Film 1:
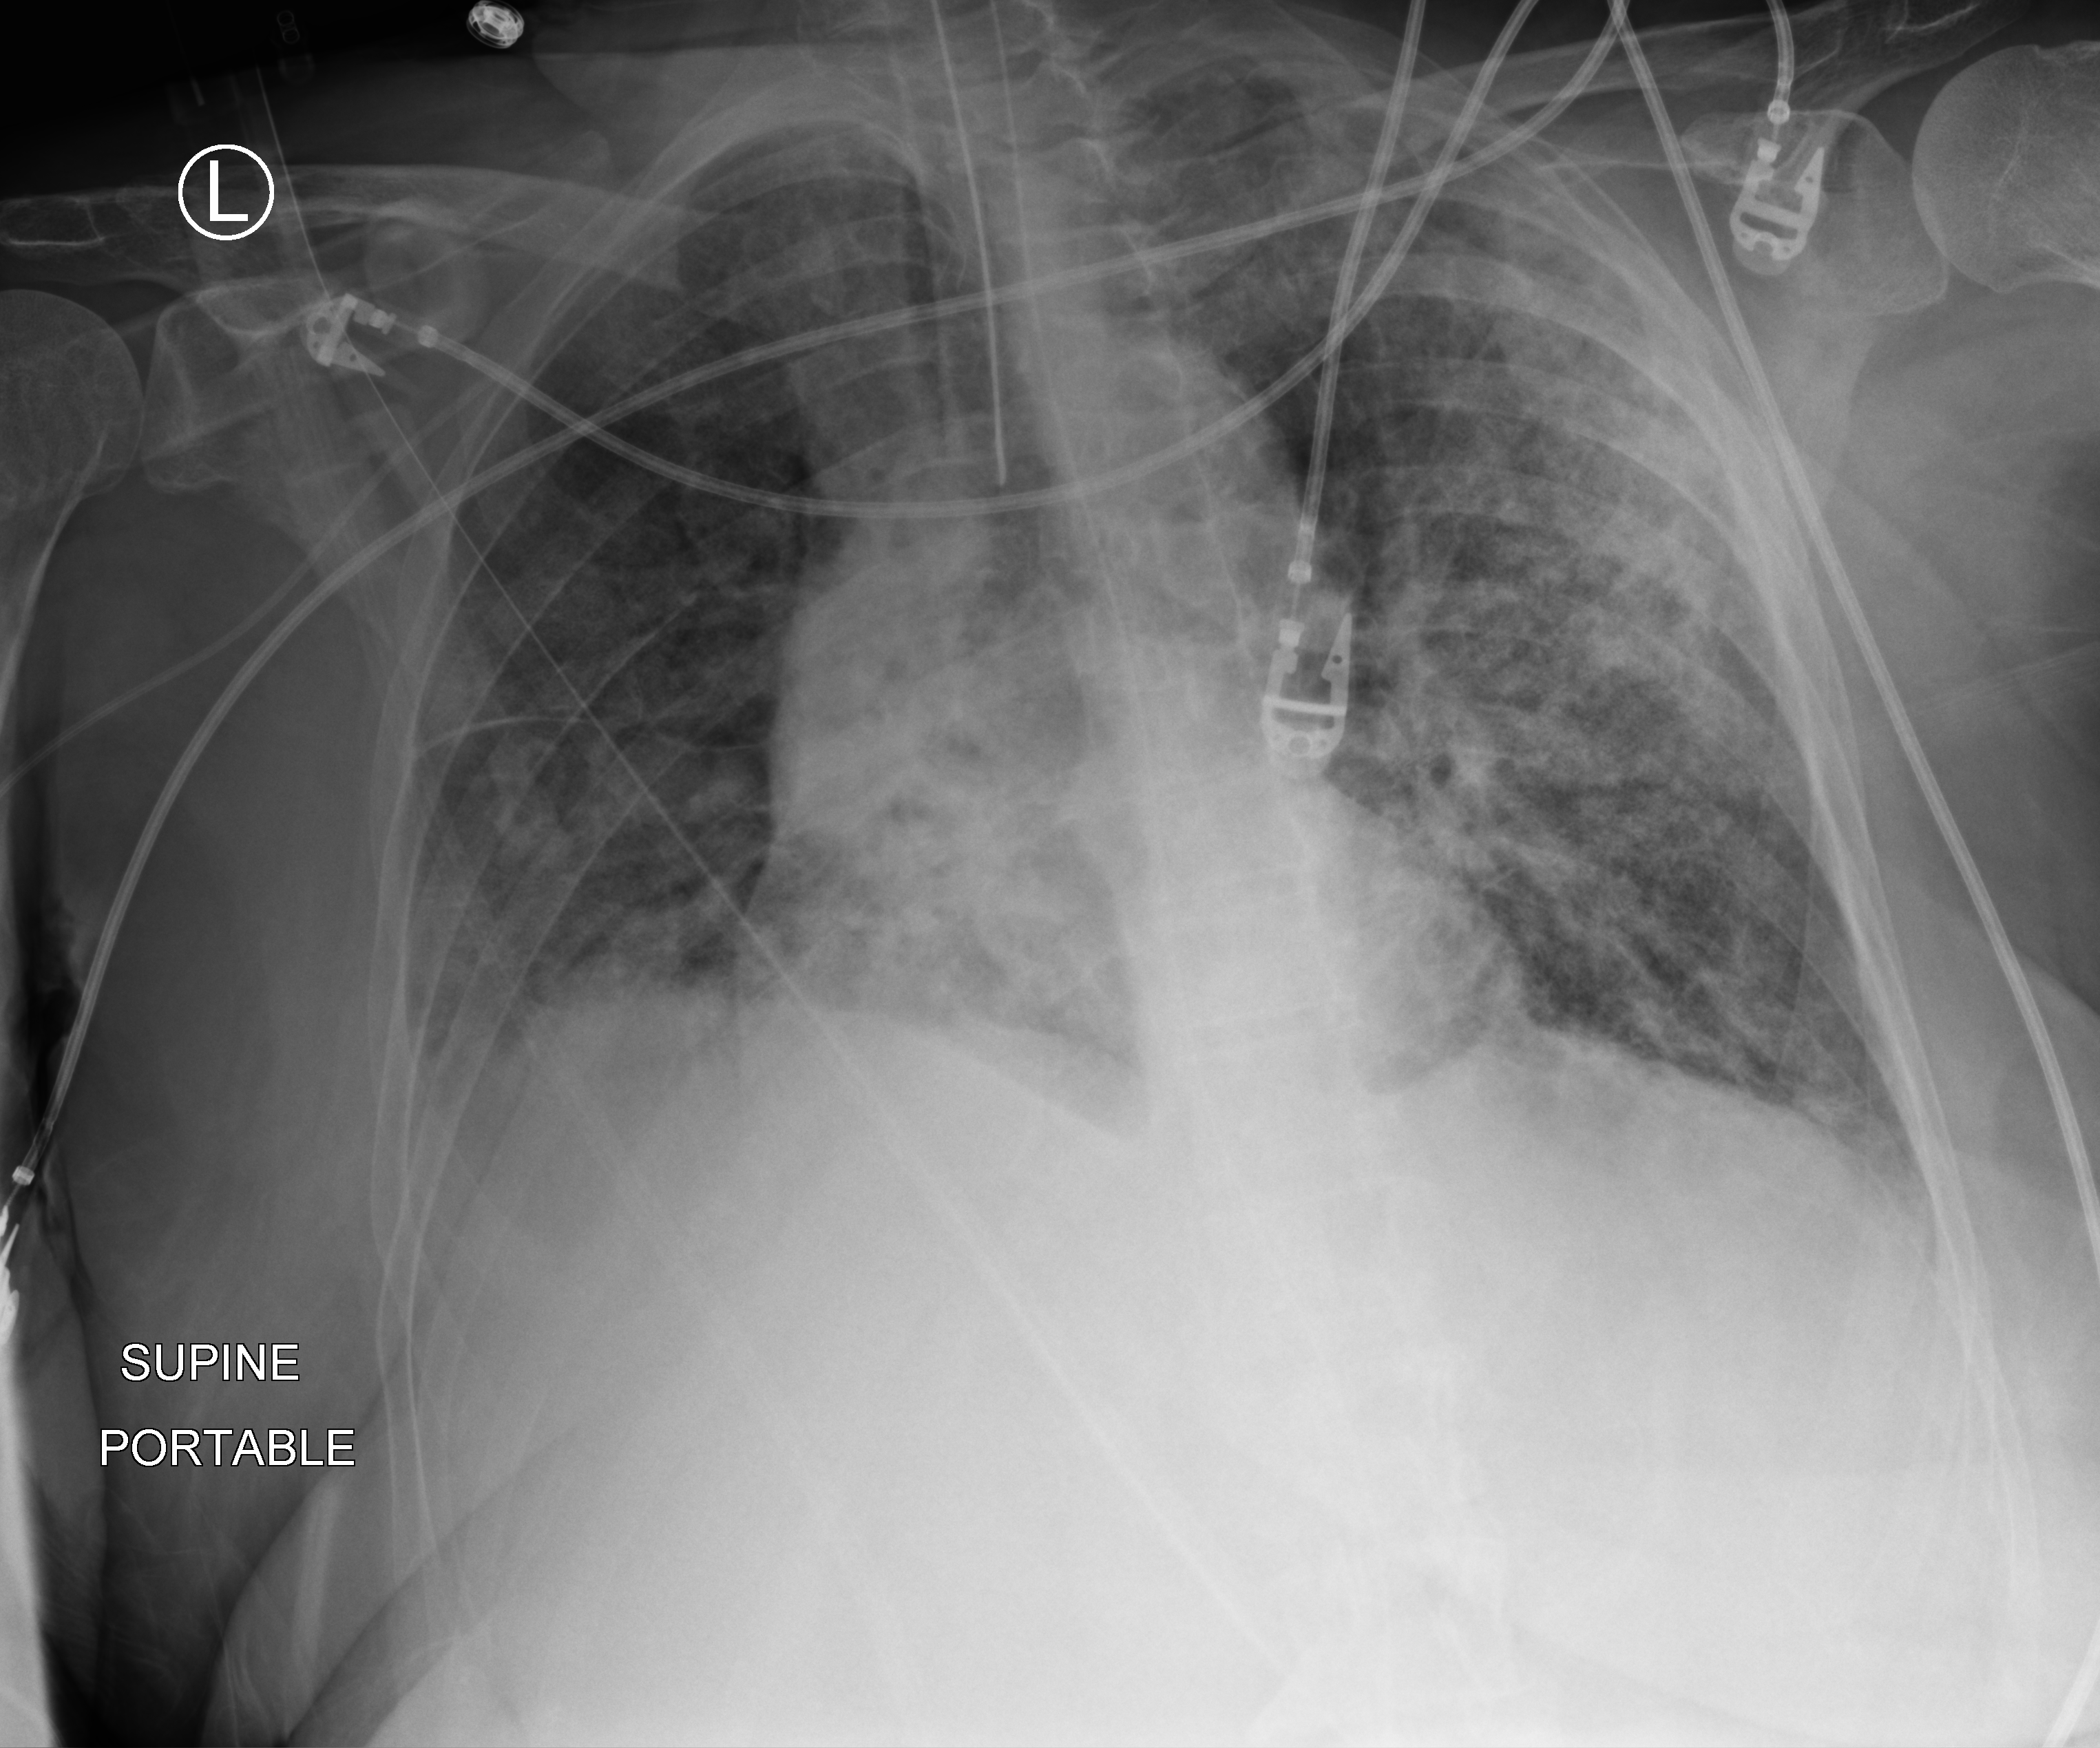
Frontal chest radiograph.
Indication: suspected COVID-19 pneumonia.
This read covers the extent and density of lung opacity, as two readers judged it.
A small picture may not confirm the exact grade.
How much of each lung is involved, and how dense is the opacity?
Right lung: one reader saw ground-glass opacity, involving over 75%; the other saw mixed opacity, mostly ground-glass, involving over 75%. Left lung: mixed opacity, mostly ground-glass, involving over 75%.
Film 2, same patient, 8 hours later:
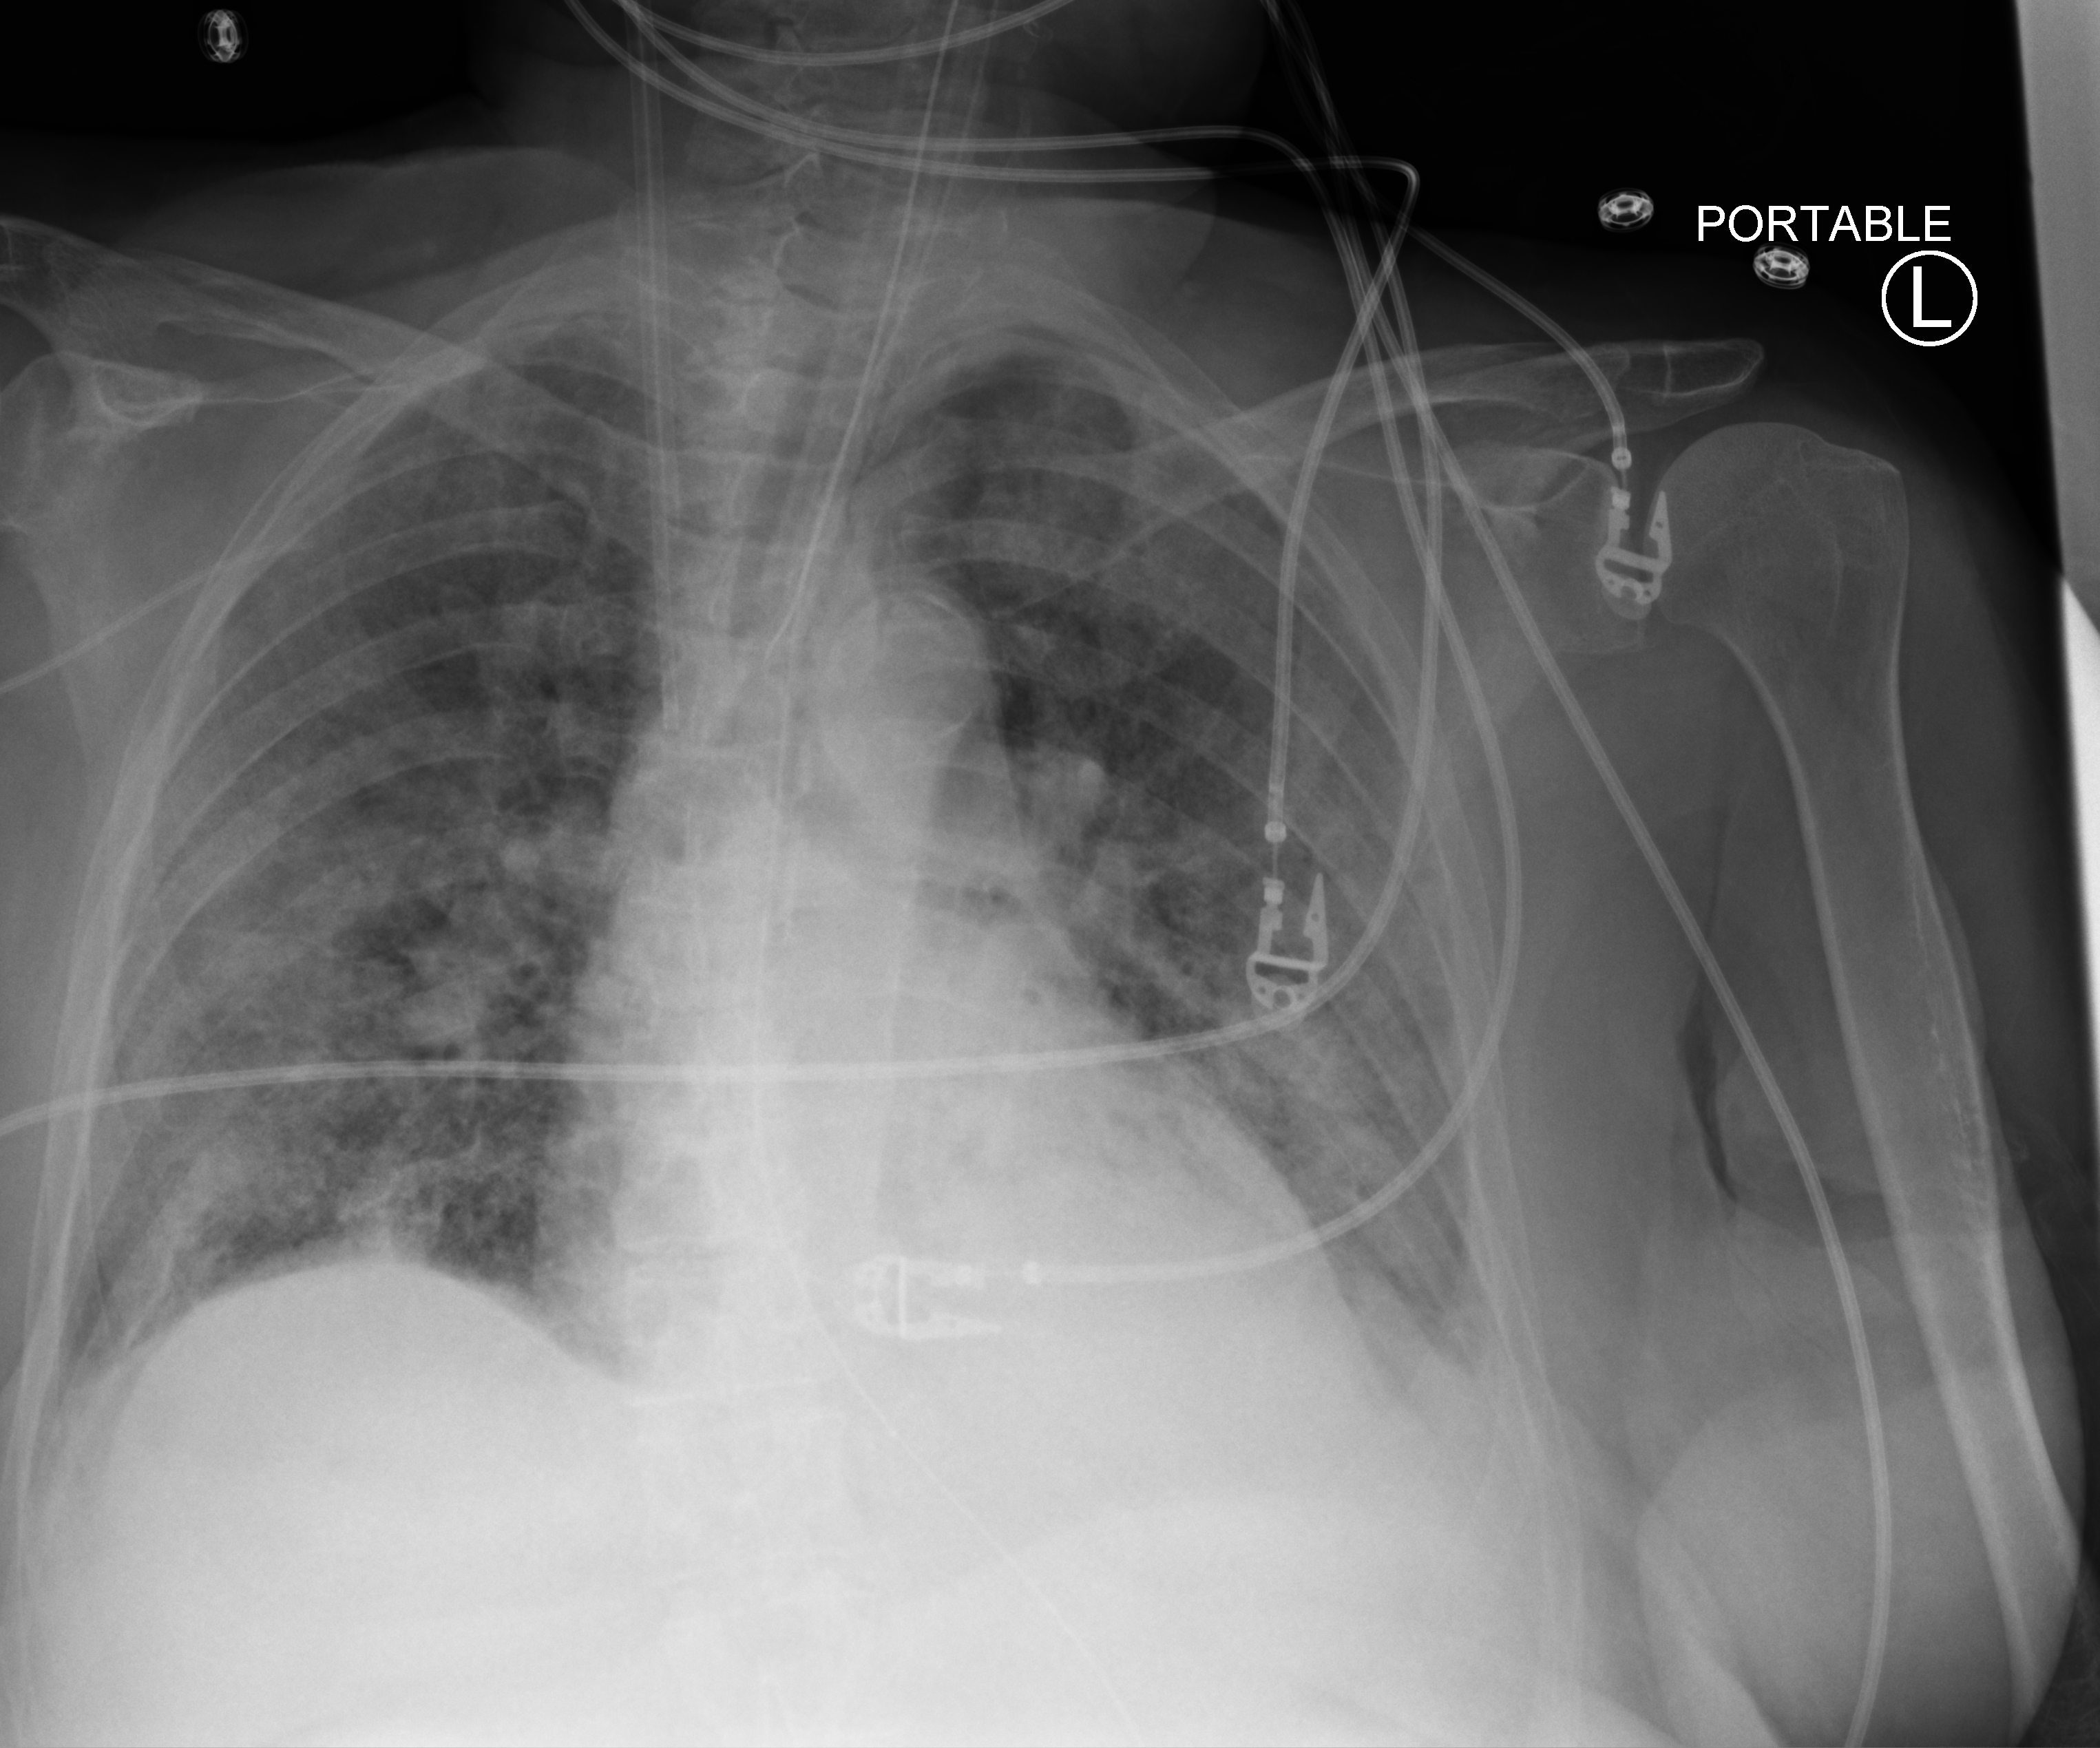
Right lung: mixed opacity, mostly ground-glass, involving over 75%. Left lung: mixed opacity, mostly ground-glass, involving over 75%.
The first and last films have the same mean total extent, 8 of 8.